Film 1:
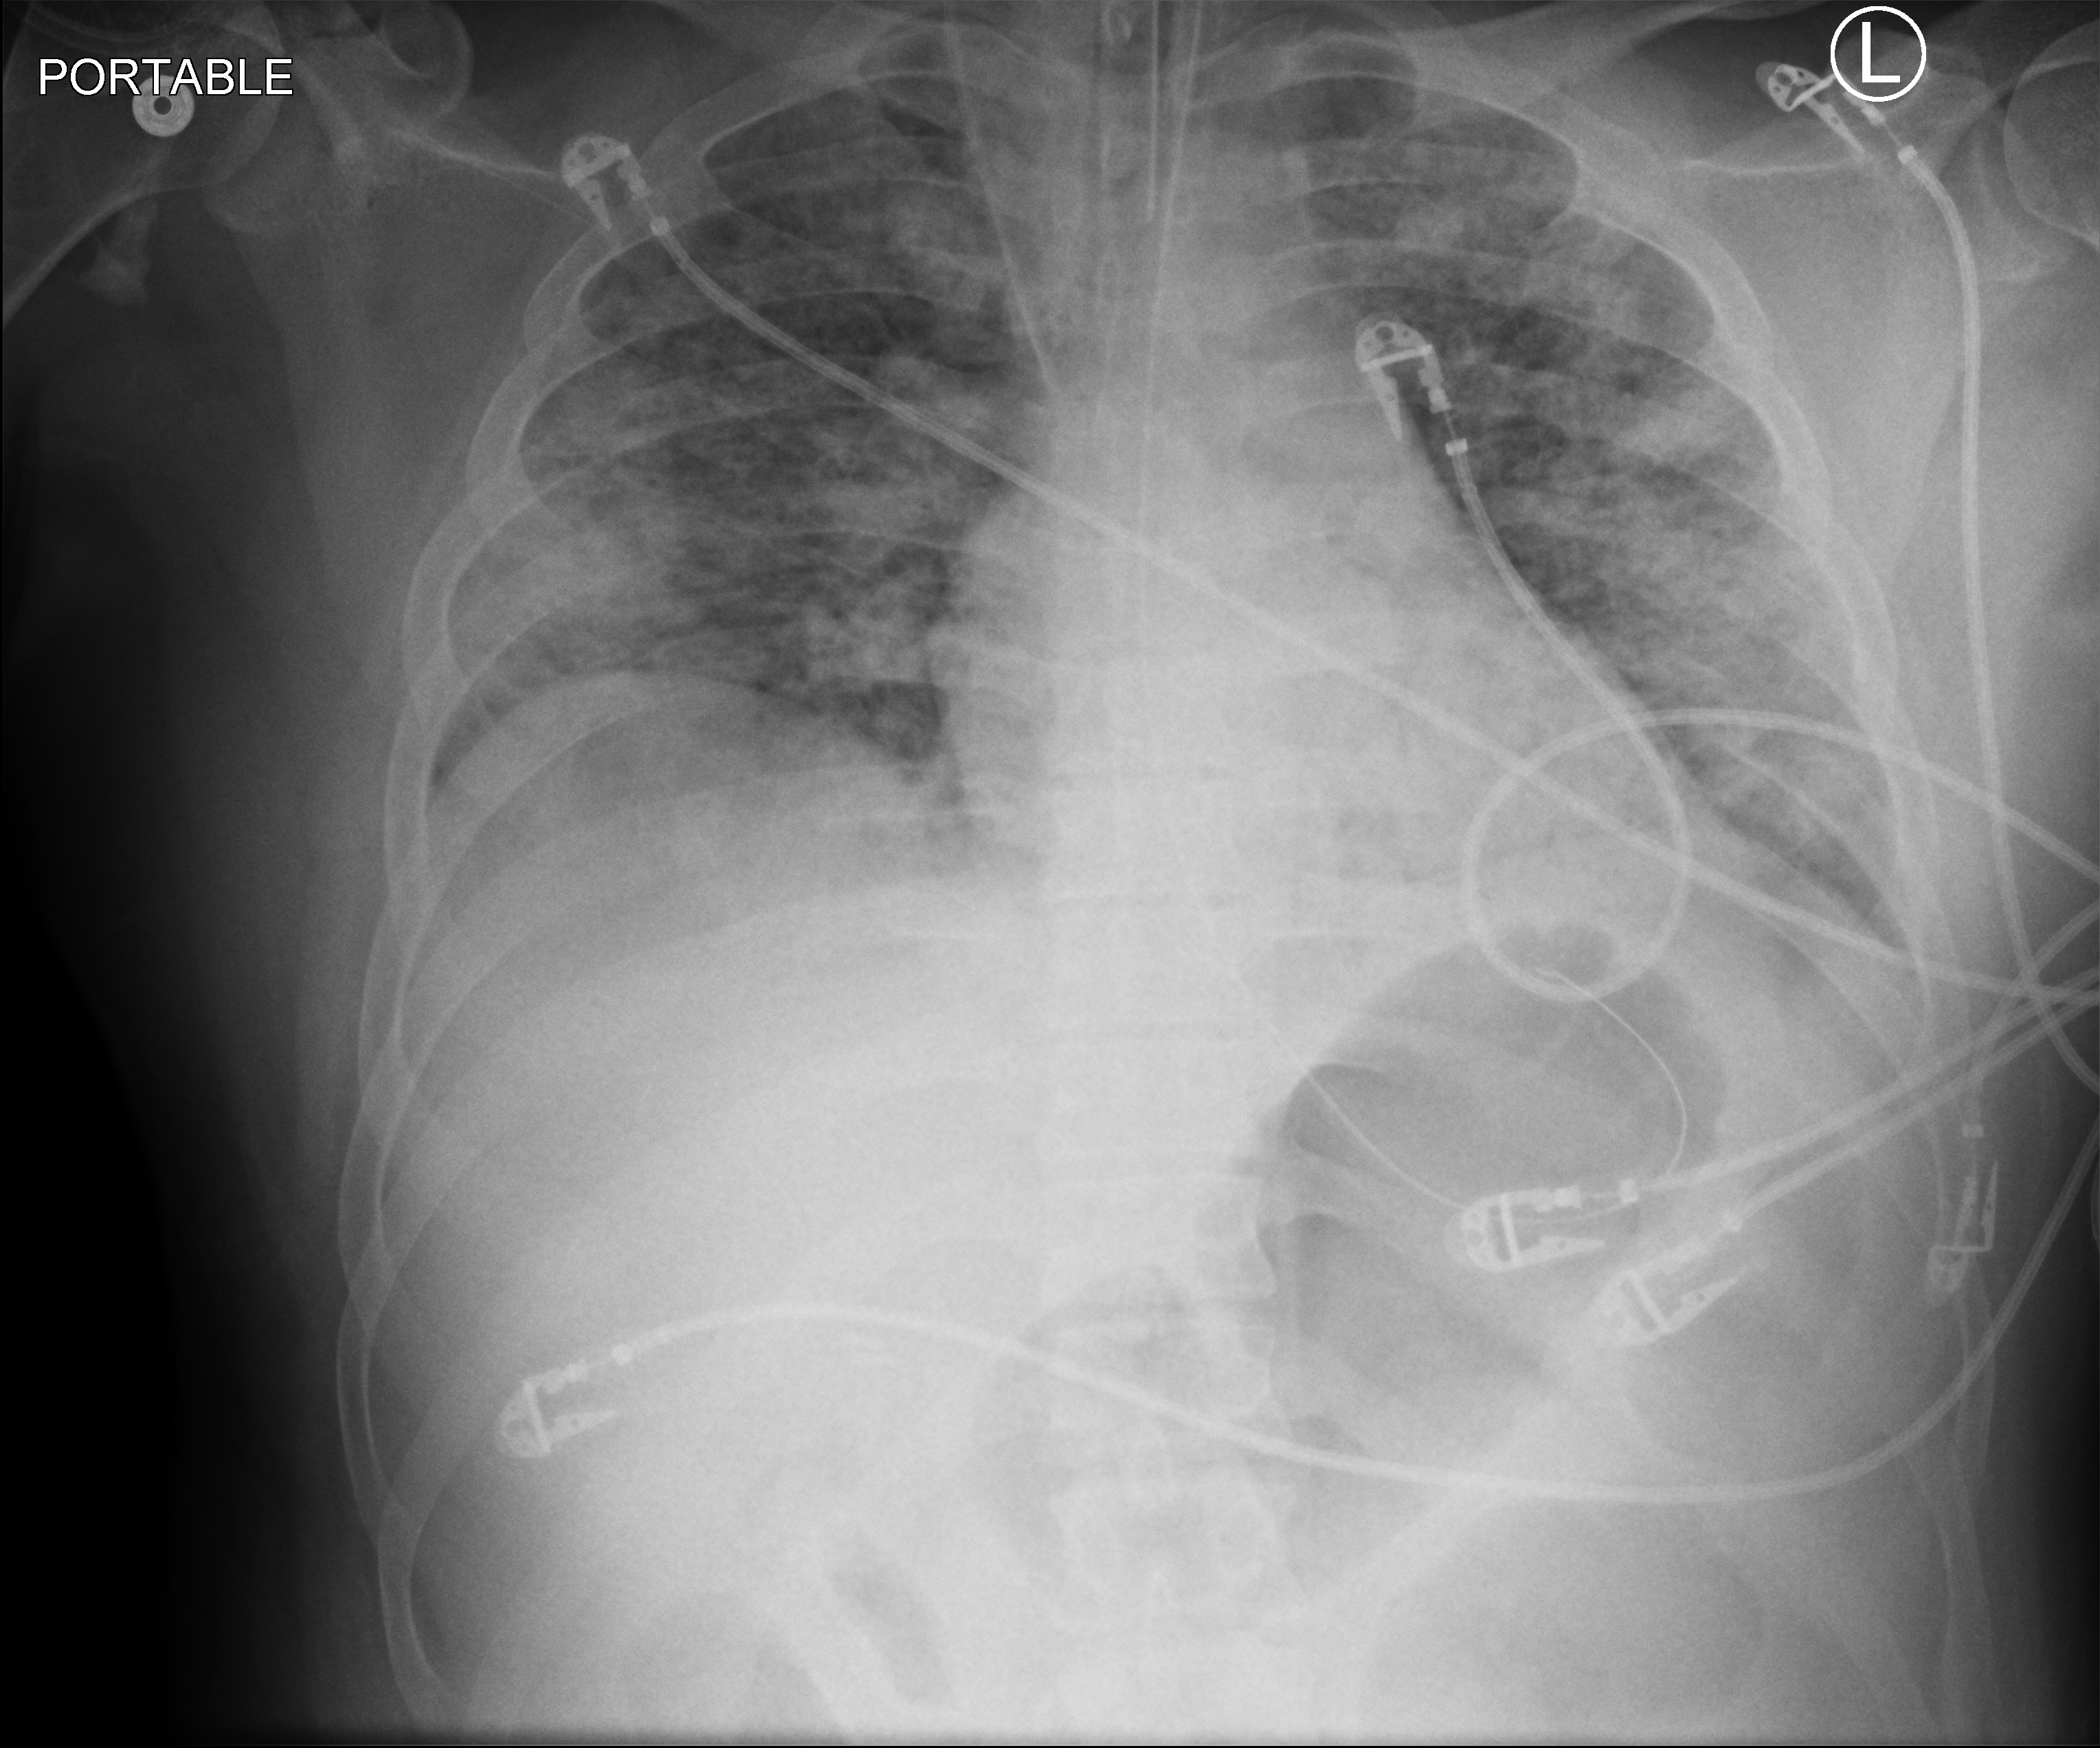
Frontal chest radiograph.
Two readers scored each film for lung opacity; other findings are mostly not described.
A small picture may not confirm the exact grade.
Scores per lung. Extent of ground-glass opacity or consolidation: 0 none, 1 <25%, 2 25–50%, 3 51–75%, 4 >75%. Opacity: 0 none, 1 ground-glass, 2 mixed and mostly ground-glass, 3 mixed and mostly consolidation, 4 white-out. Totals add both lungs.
{"reads": [{"right_extent": 4, "right_opacity": 3, "left_extent": 4, "left_opacity": 3}, {"right_extent": 4, "right_opacity": 3, "left_extent": 4, "left_opacity": 3}]}
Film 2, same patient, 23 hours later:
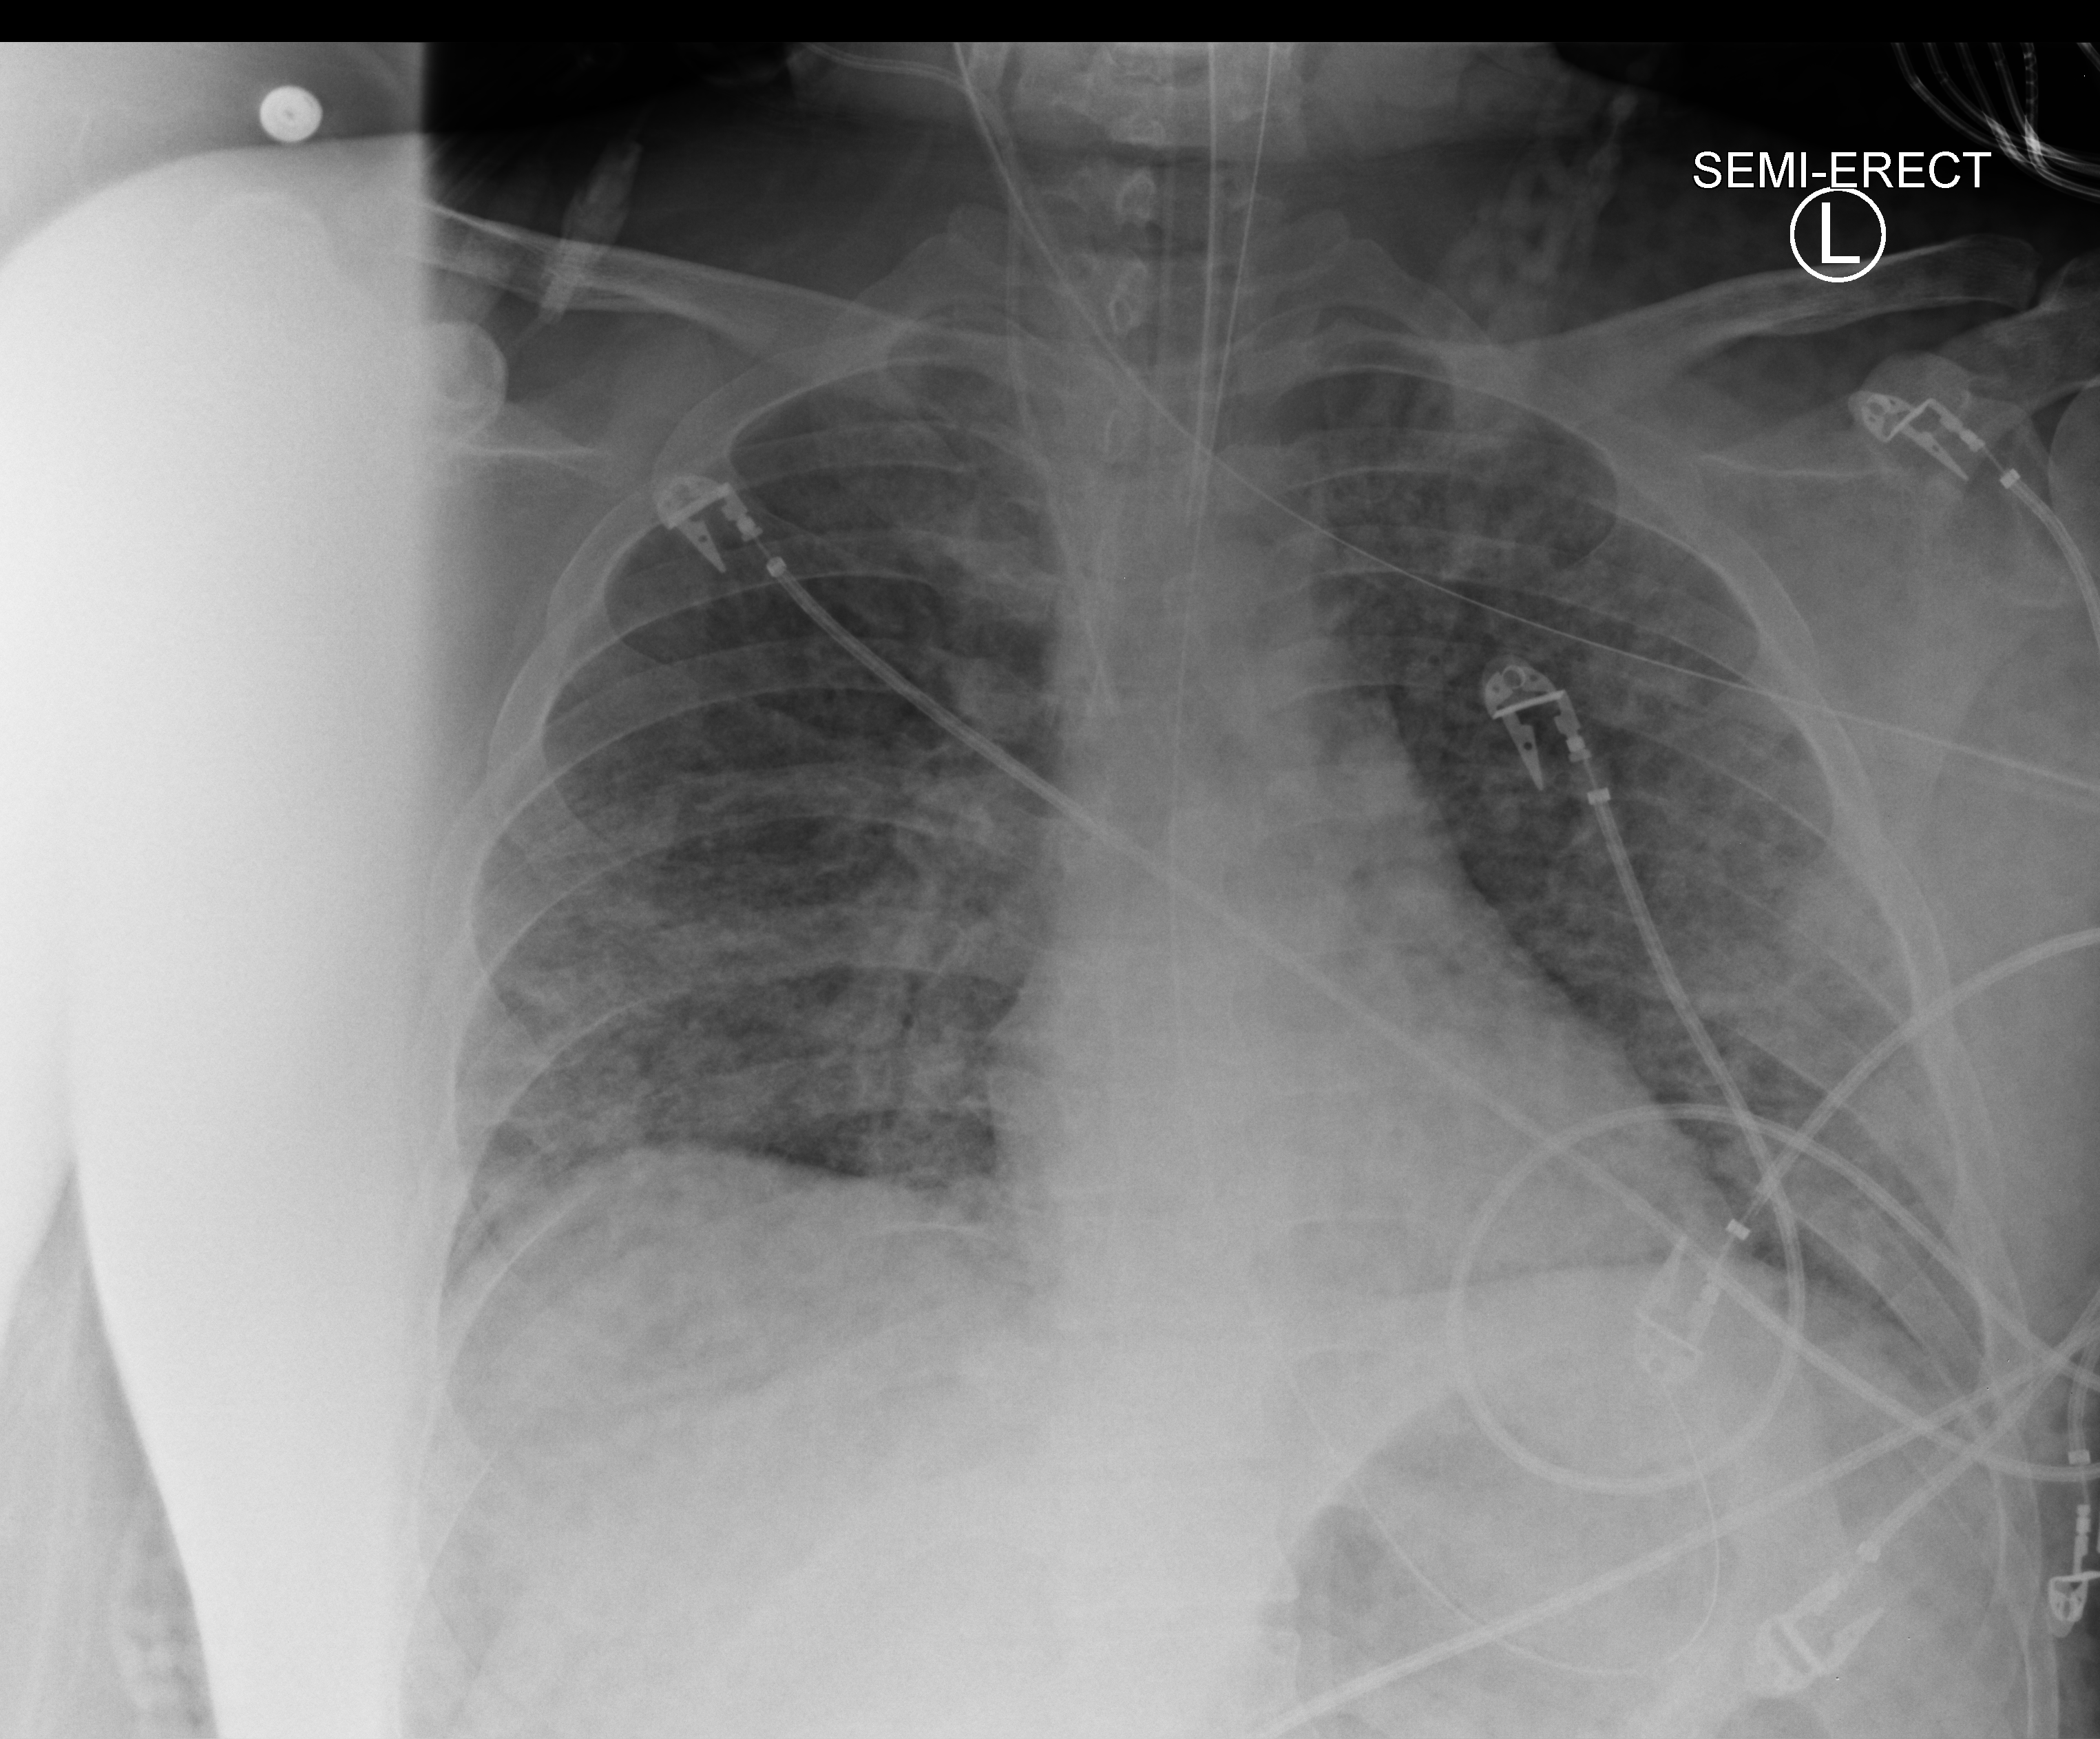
{"reads": [{"right_extent": 4, "right_opacity": 1, "left_extent": 4, "left_opacity": 2}, {"right_extent": 3, "right_opacity": 2, "left_extent": 3, "left_opacity": 2}]}
From the first film to the last, mean total extent fell from 8 to 7 of 8.